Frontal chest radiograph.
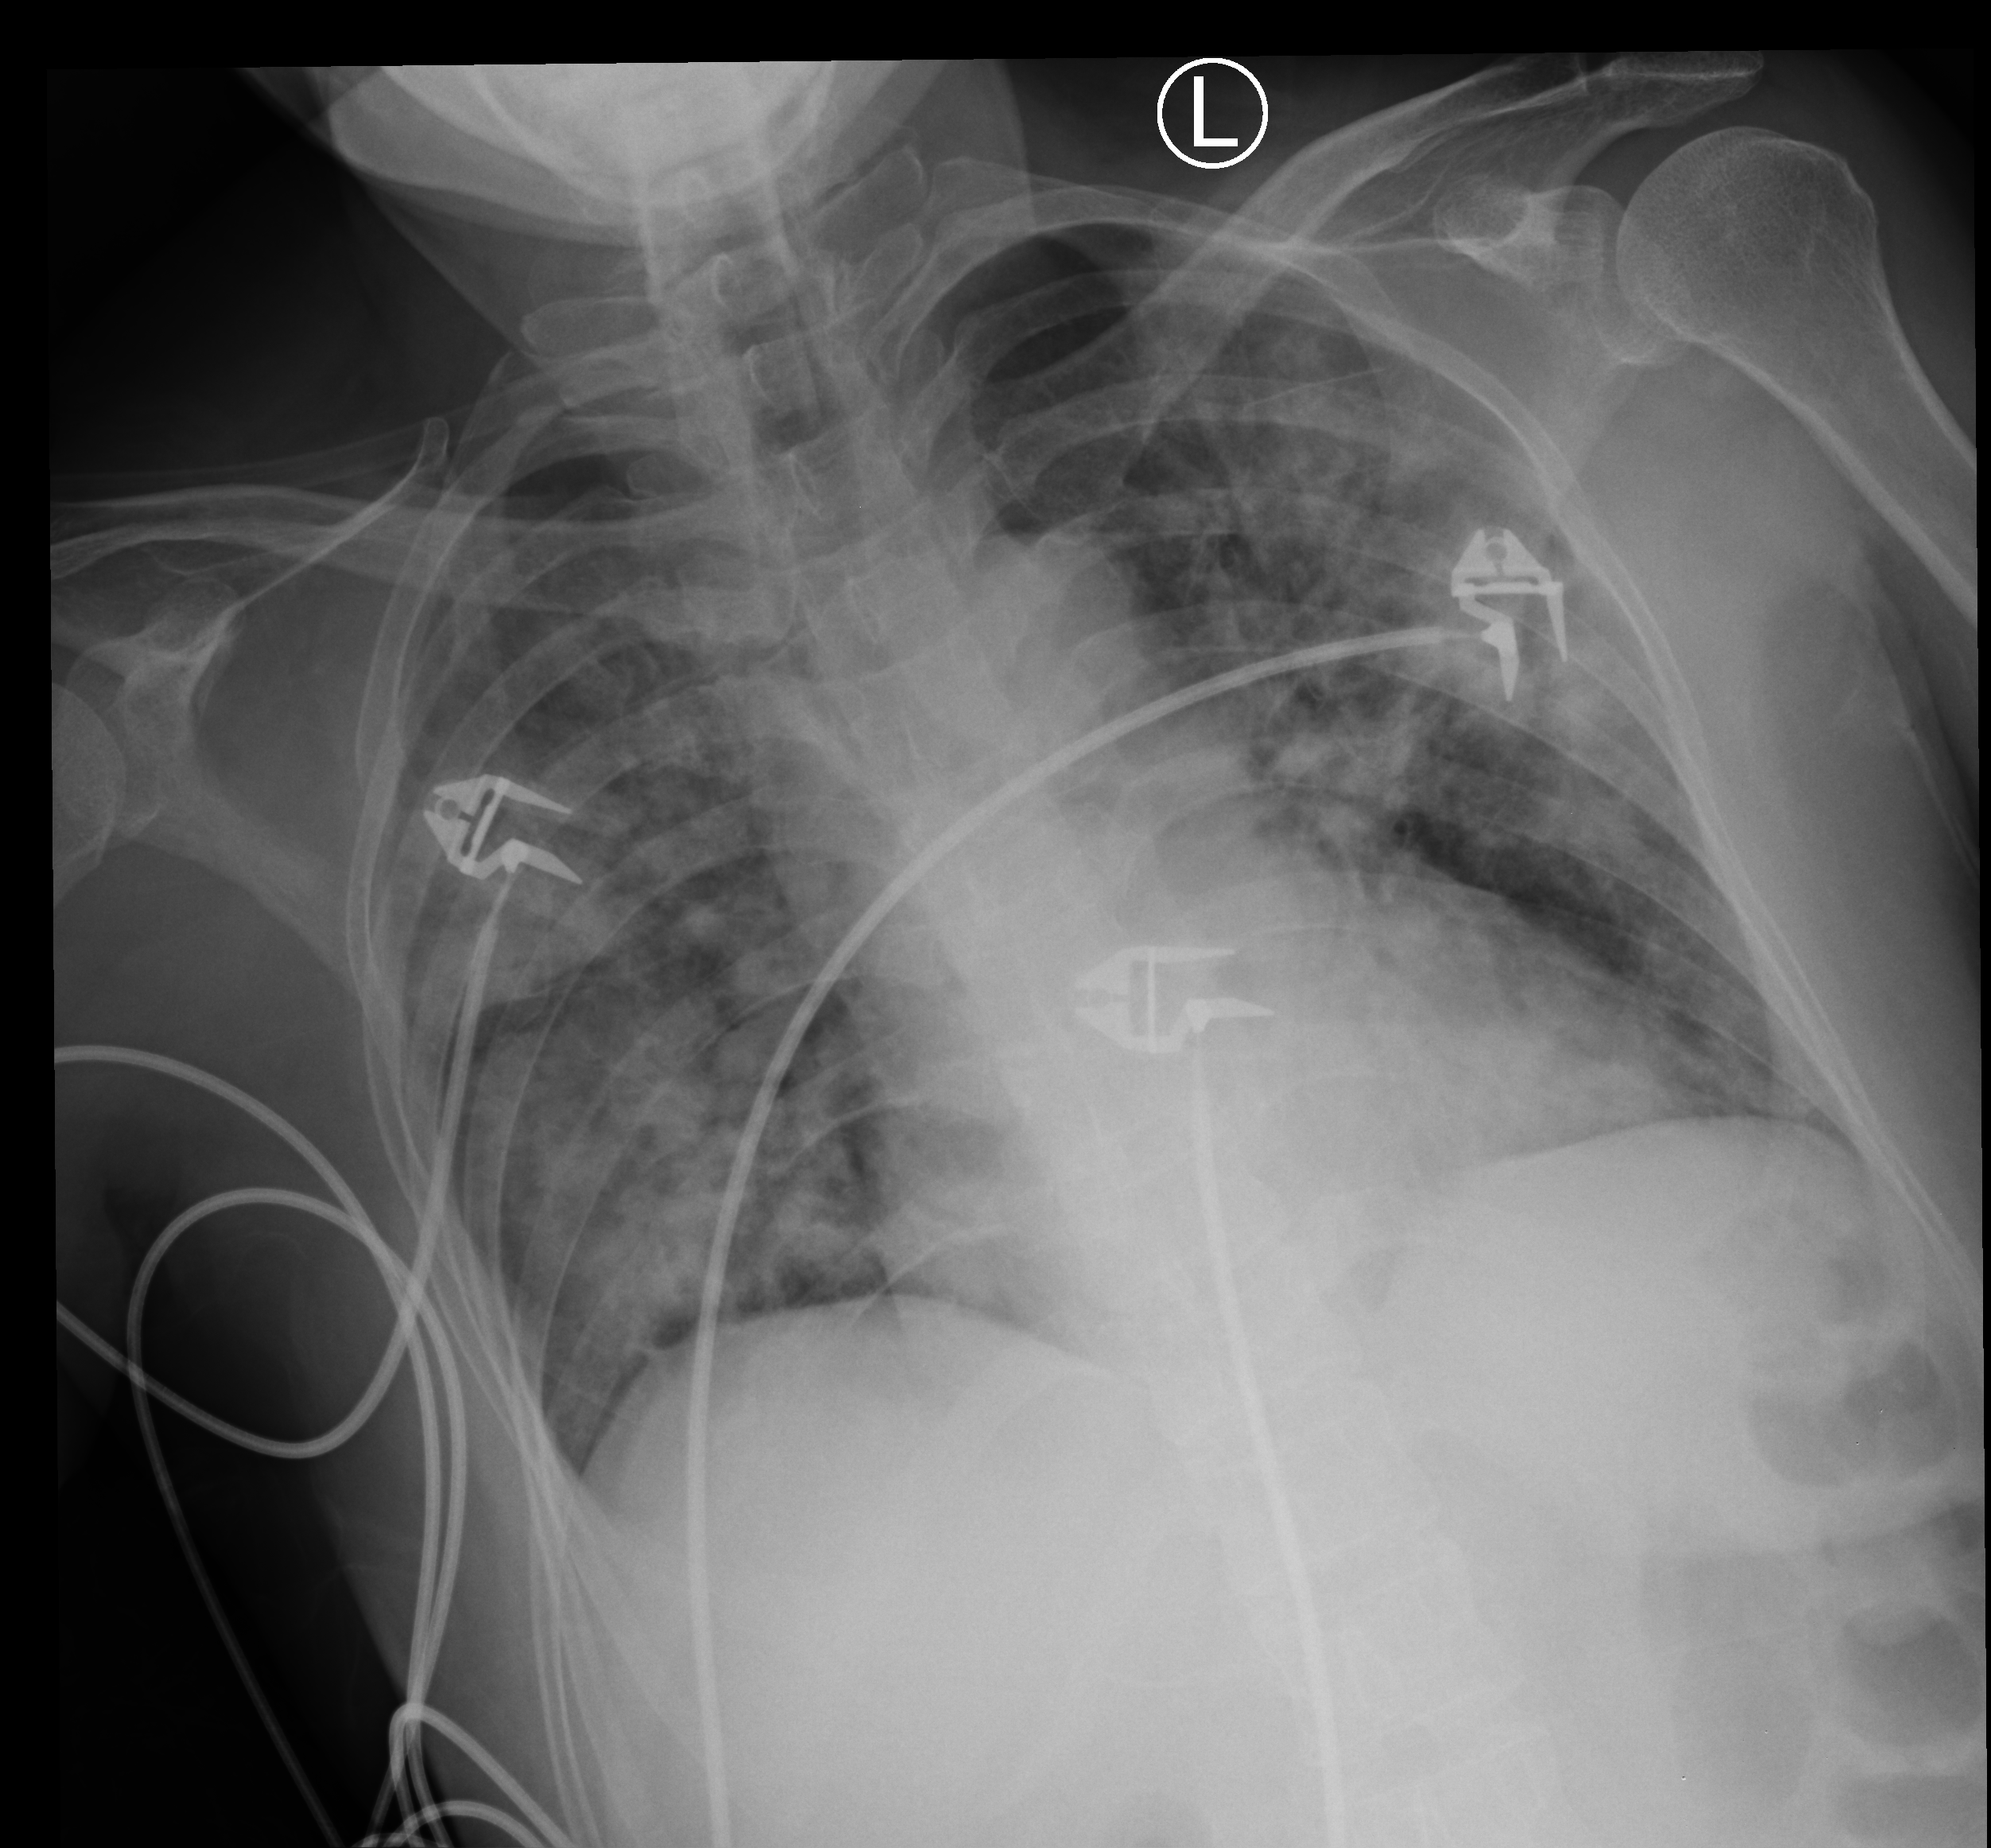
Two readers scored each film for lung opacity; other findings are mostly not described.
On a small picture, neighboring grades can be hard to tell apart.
Right lung: one reader saw mixed opacity, mostly consolidation, involving over 75%; the other saw the densest grade of opacity (grade 4, white-out), involving over 75%. Left lung: mixed opacity, mostly consolidation, involving over 75%.